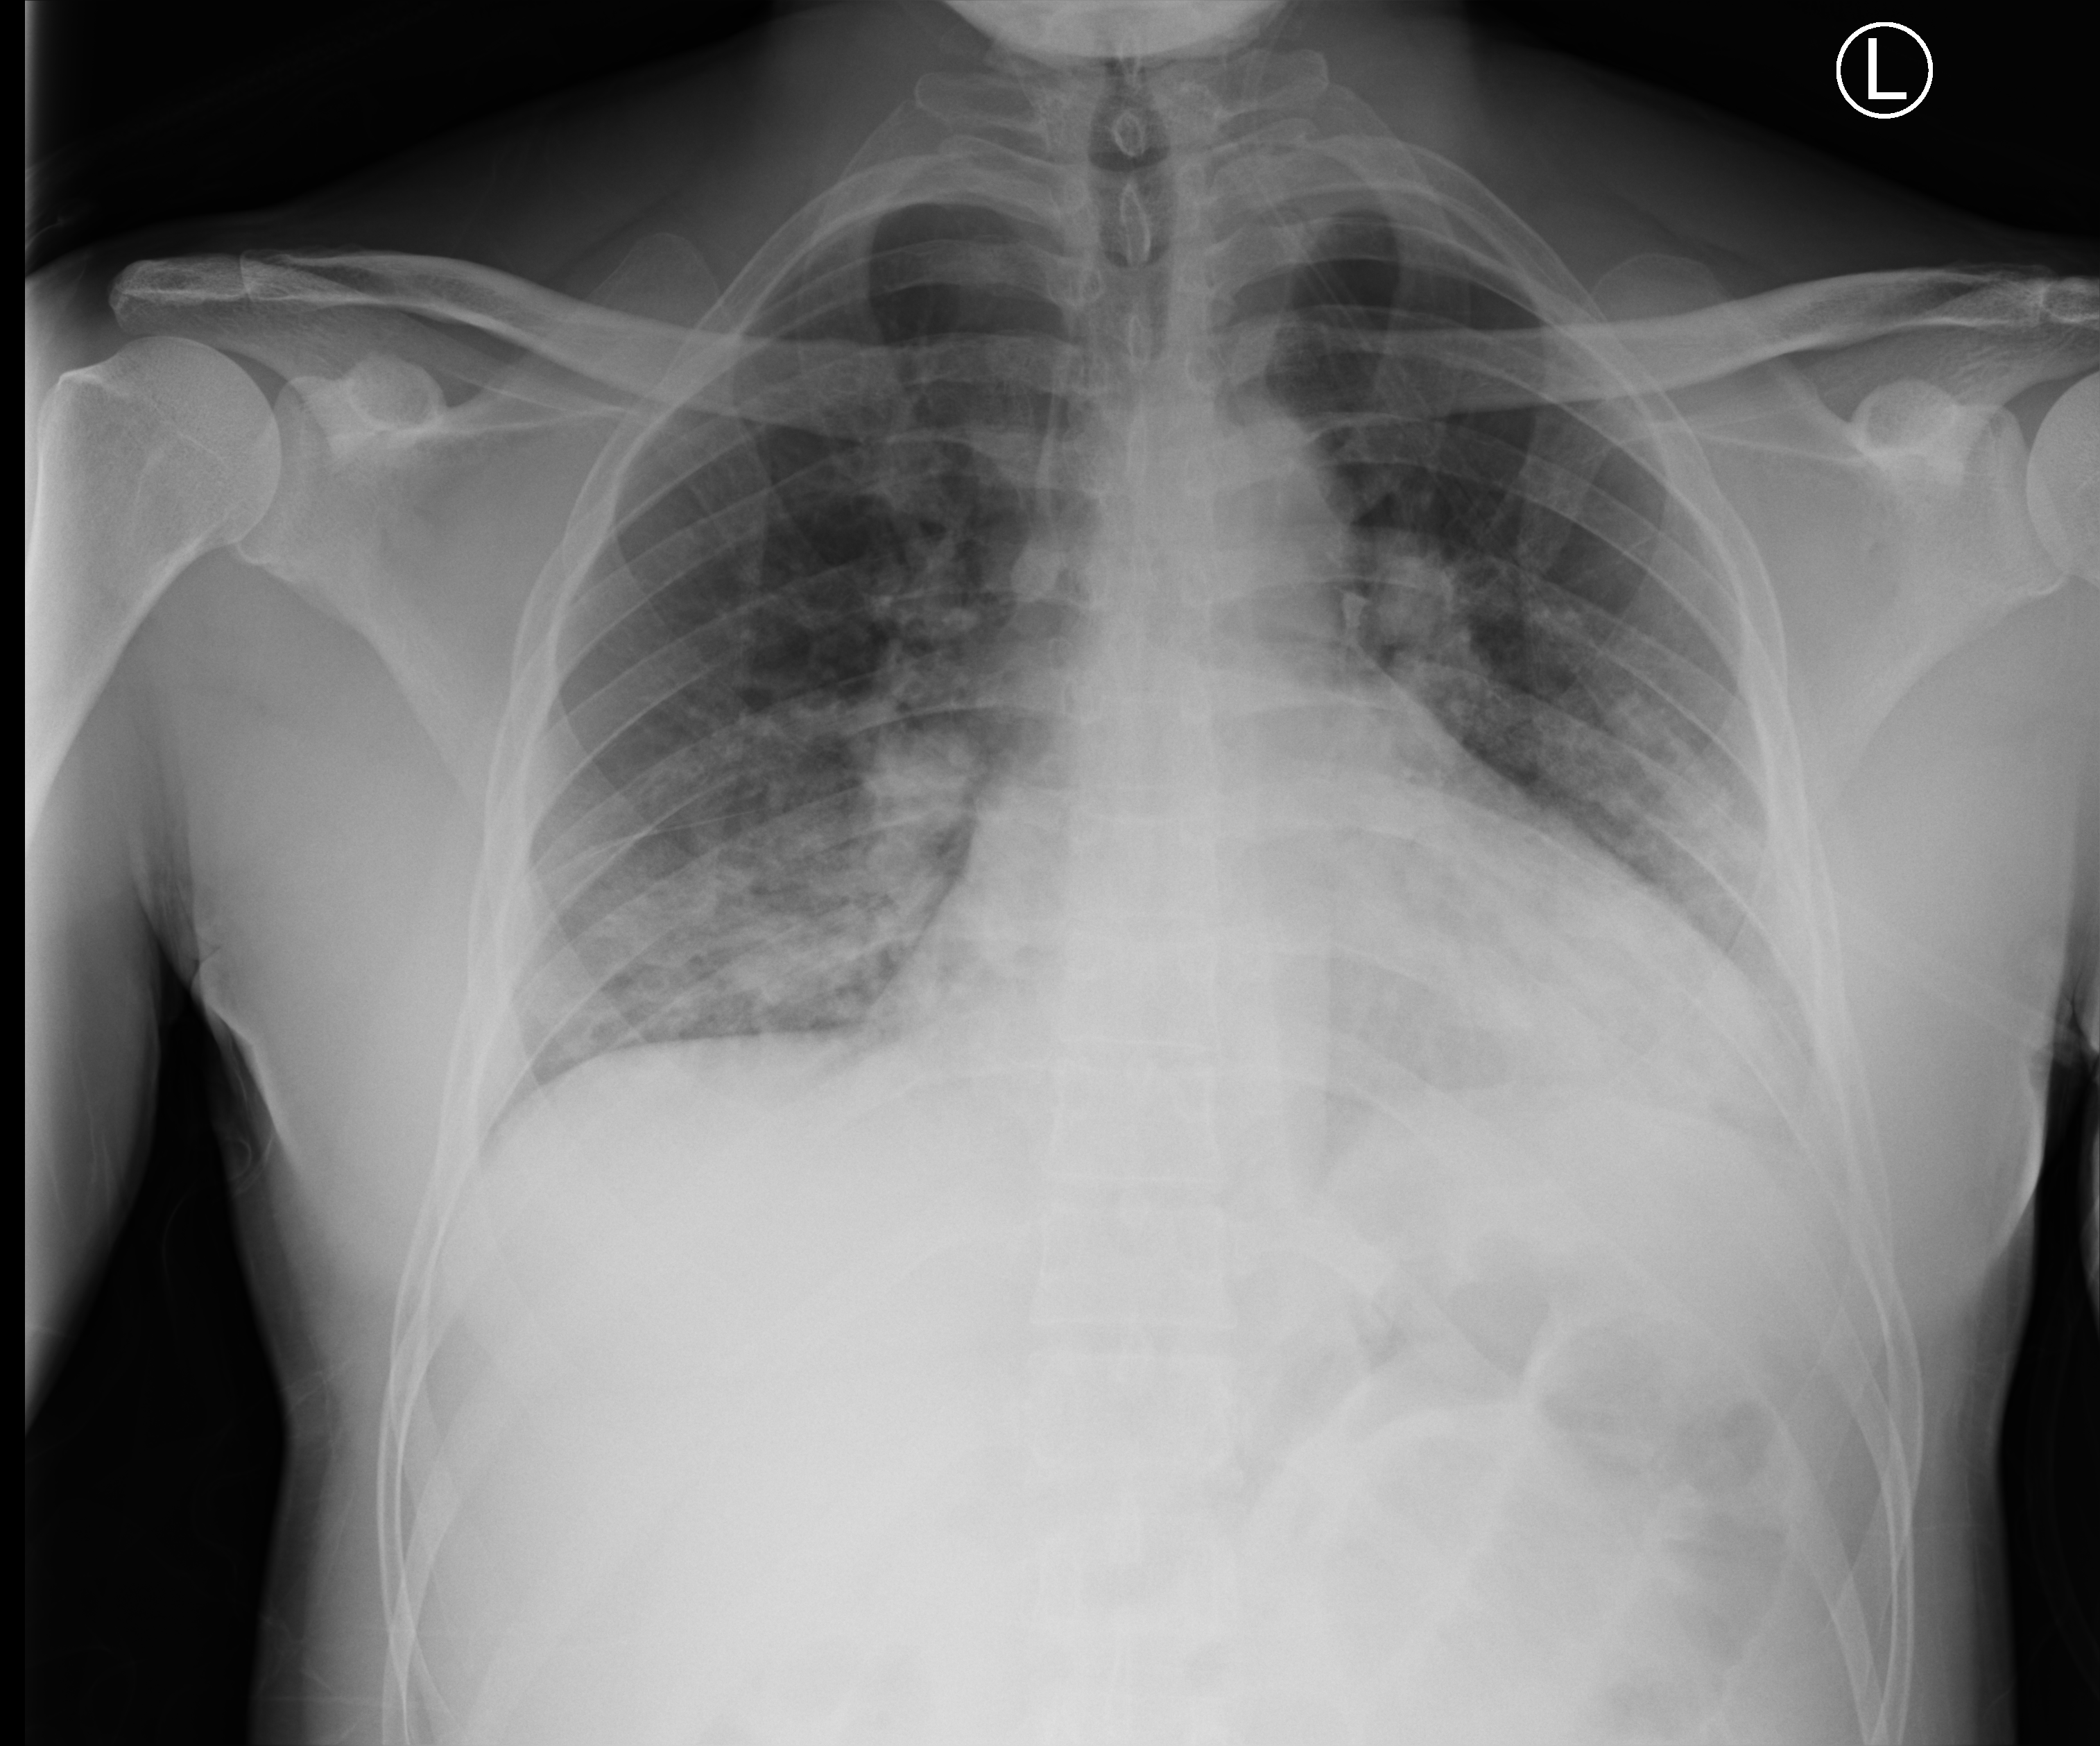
Frontal chest film.
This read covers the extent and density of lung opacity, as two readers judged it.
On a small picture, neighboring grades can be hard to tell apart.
Right lung: one reader saw mixed opacity, mostly ground-glass, involving 25–50%; the other saw mixed opacity, mostly consolidation, involving 25–50%. Left lung: one reader saw mixed opacity, mostly ground-glass, involving 25–50%; the other saw mixed opacity, mostly consolidation, involving 25–50%.